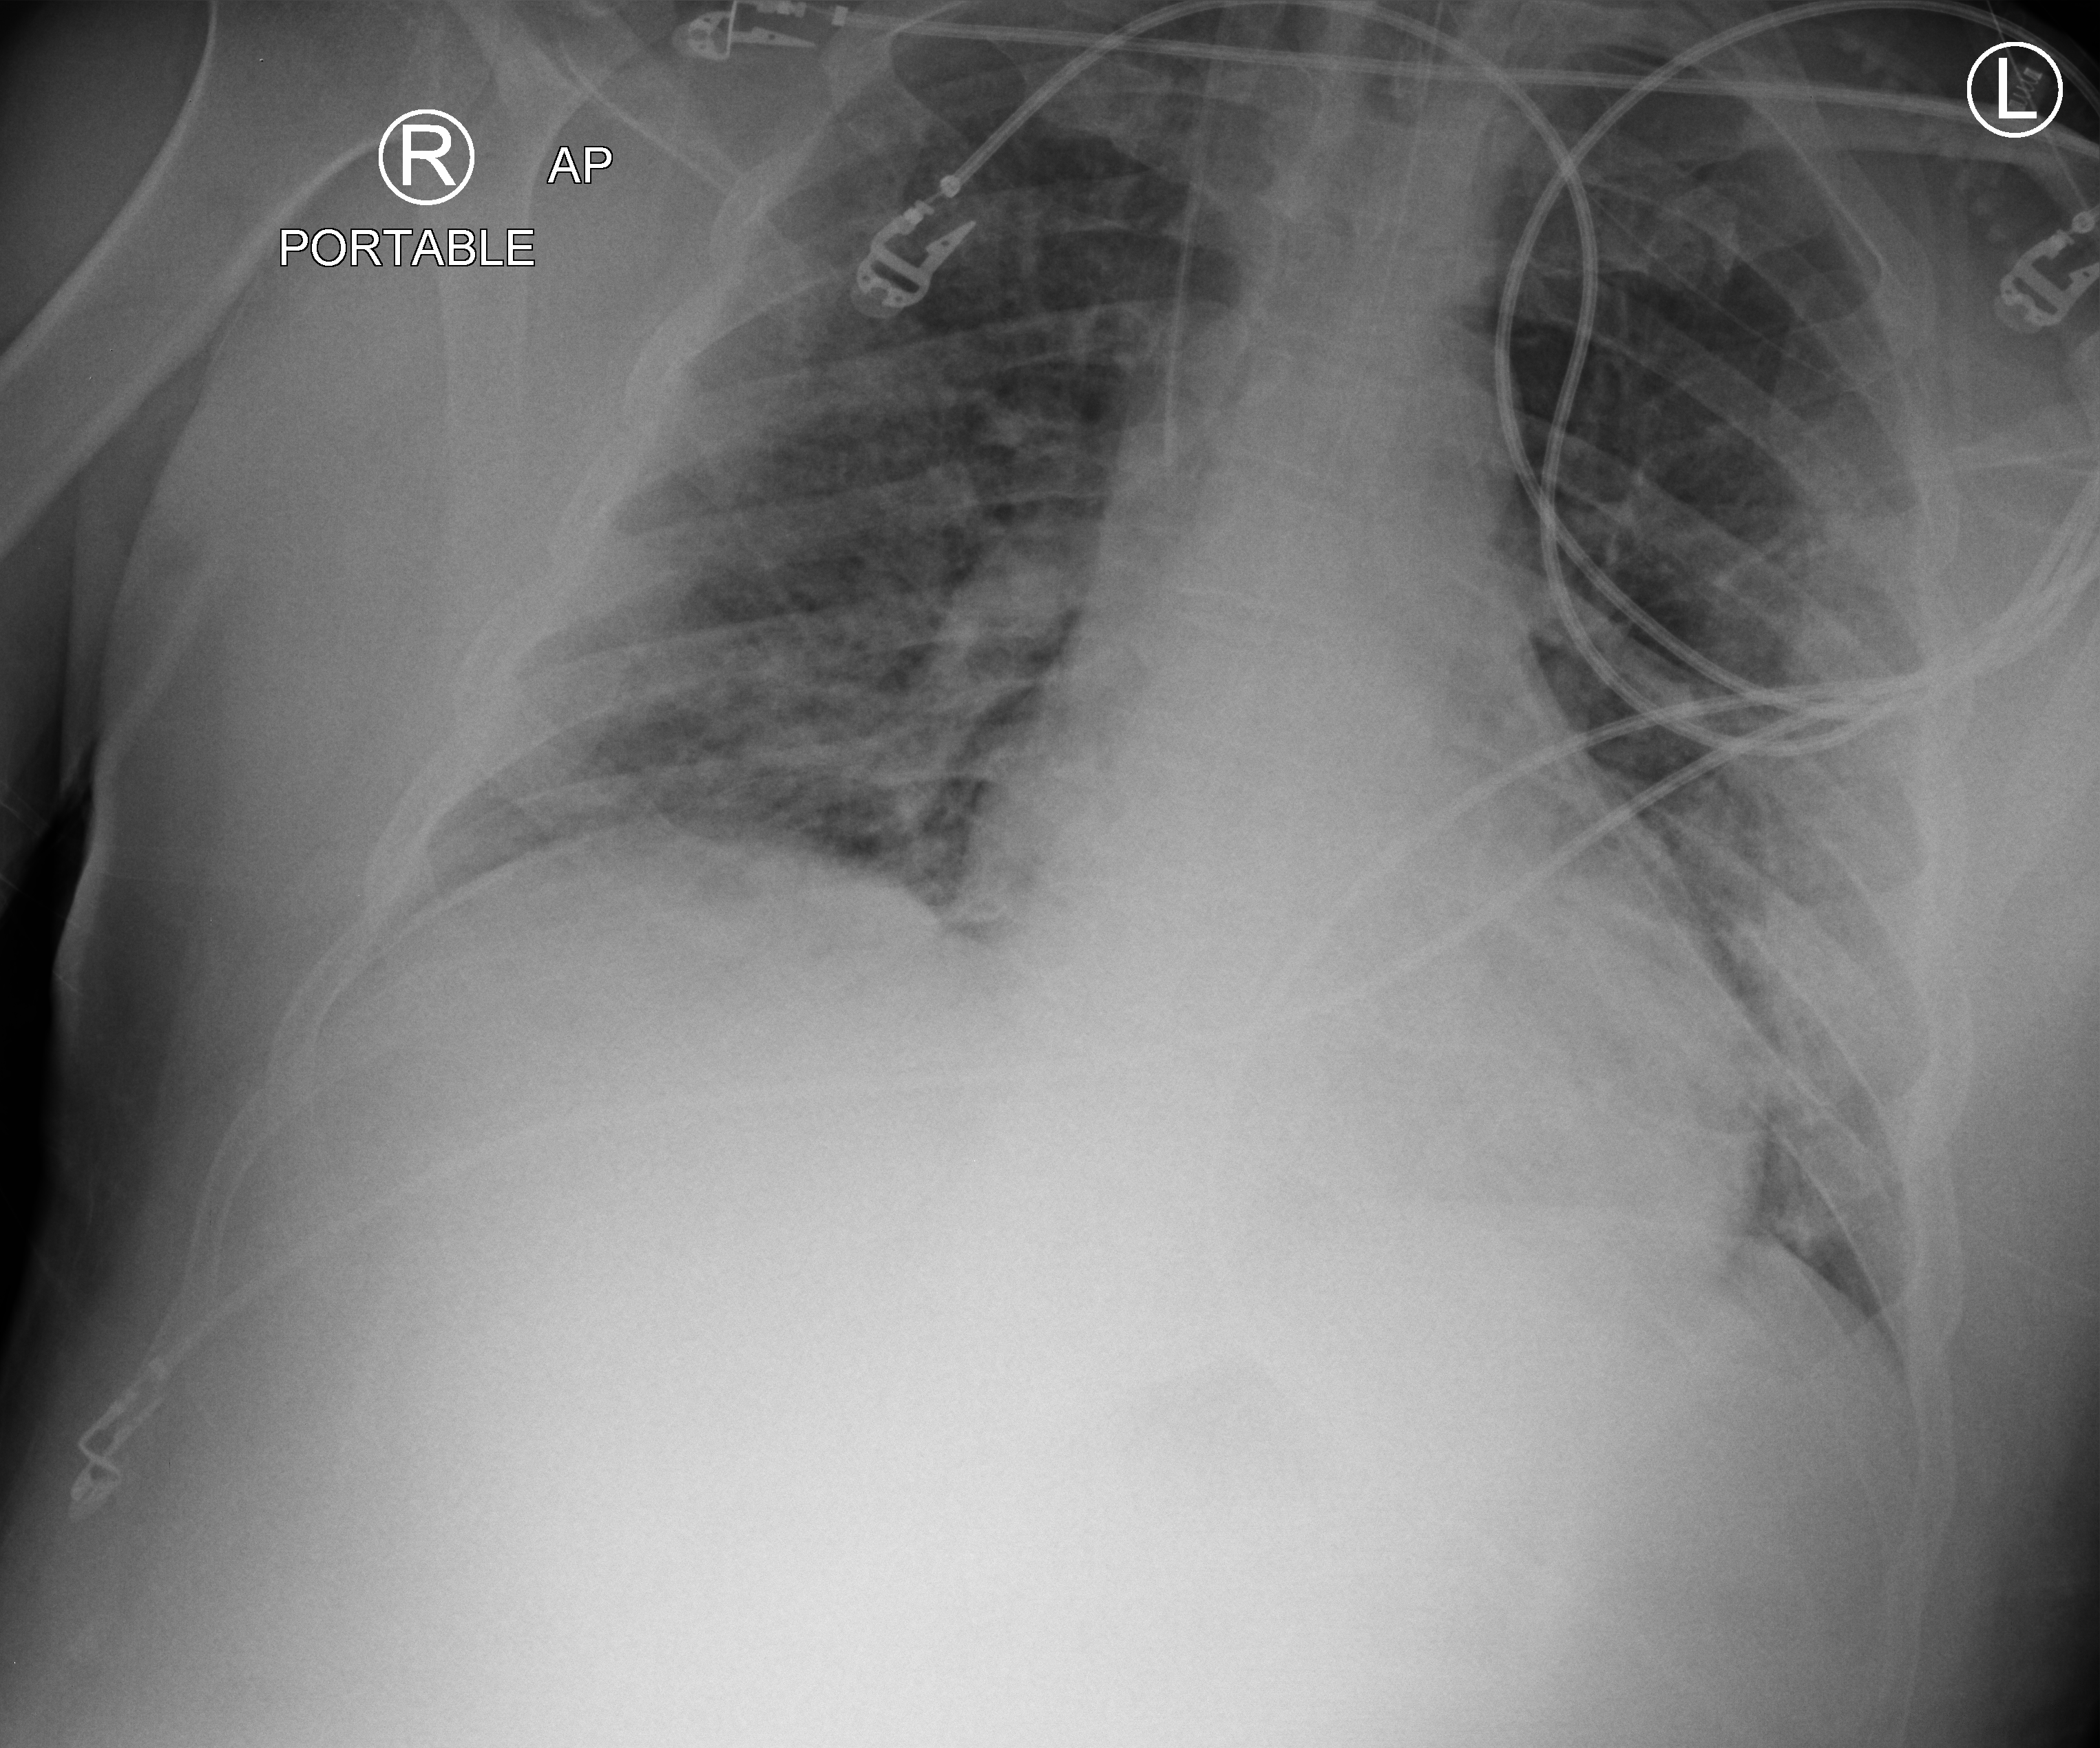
Chest X-ray, frontal view.
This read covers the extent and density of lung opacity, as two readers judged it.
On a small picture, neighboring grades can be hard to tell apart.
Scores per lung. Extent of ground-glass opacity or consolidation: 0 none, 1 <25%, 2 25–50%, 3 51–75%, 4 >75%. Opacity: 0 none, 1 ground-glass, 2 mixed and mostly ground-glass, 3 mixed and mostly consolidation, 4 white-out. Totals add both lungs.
Reader 1: extent right 3, left 2 (total 5); opacity right 1, left 2 (total 3).
Reader 2: extent right 3, left 2 (total 5); opacity right 1, left 2 (total 3).